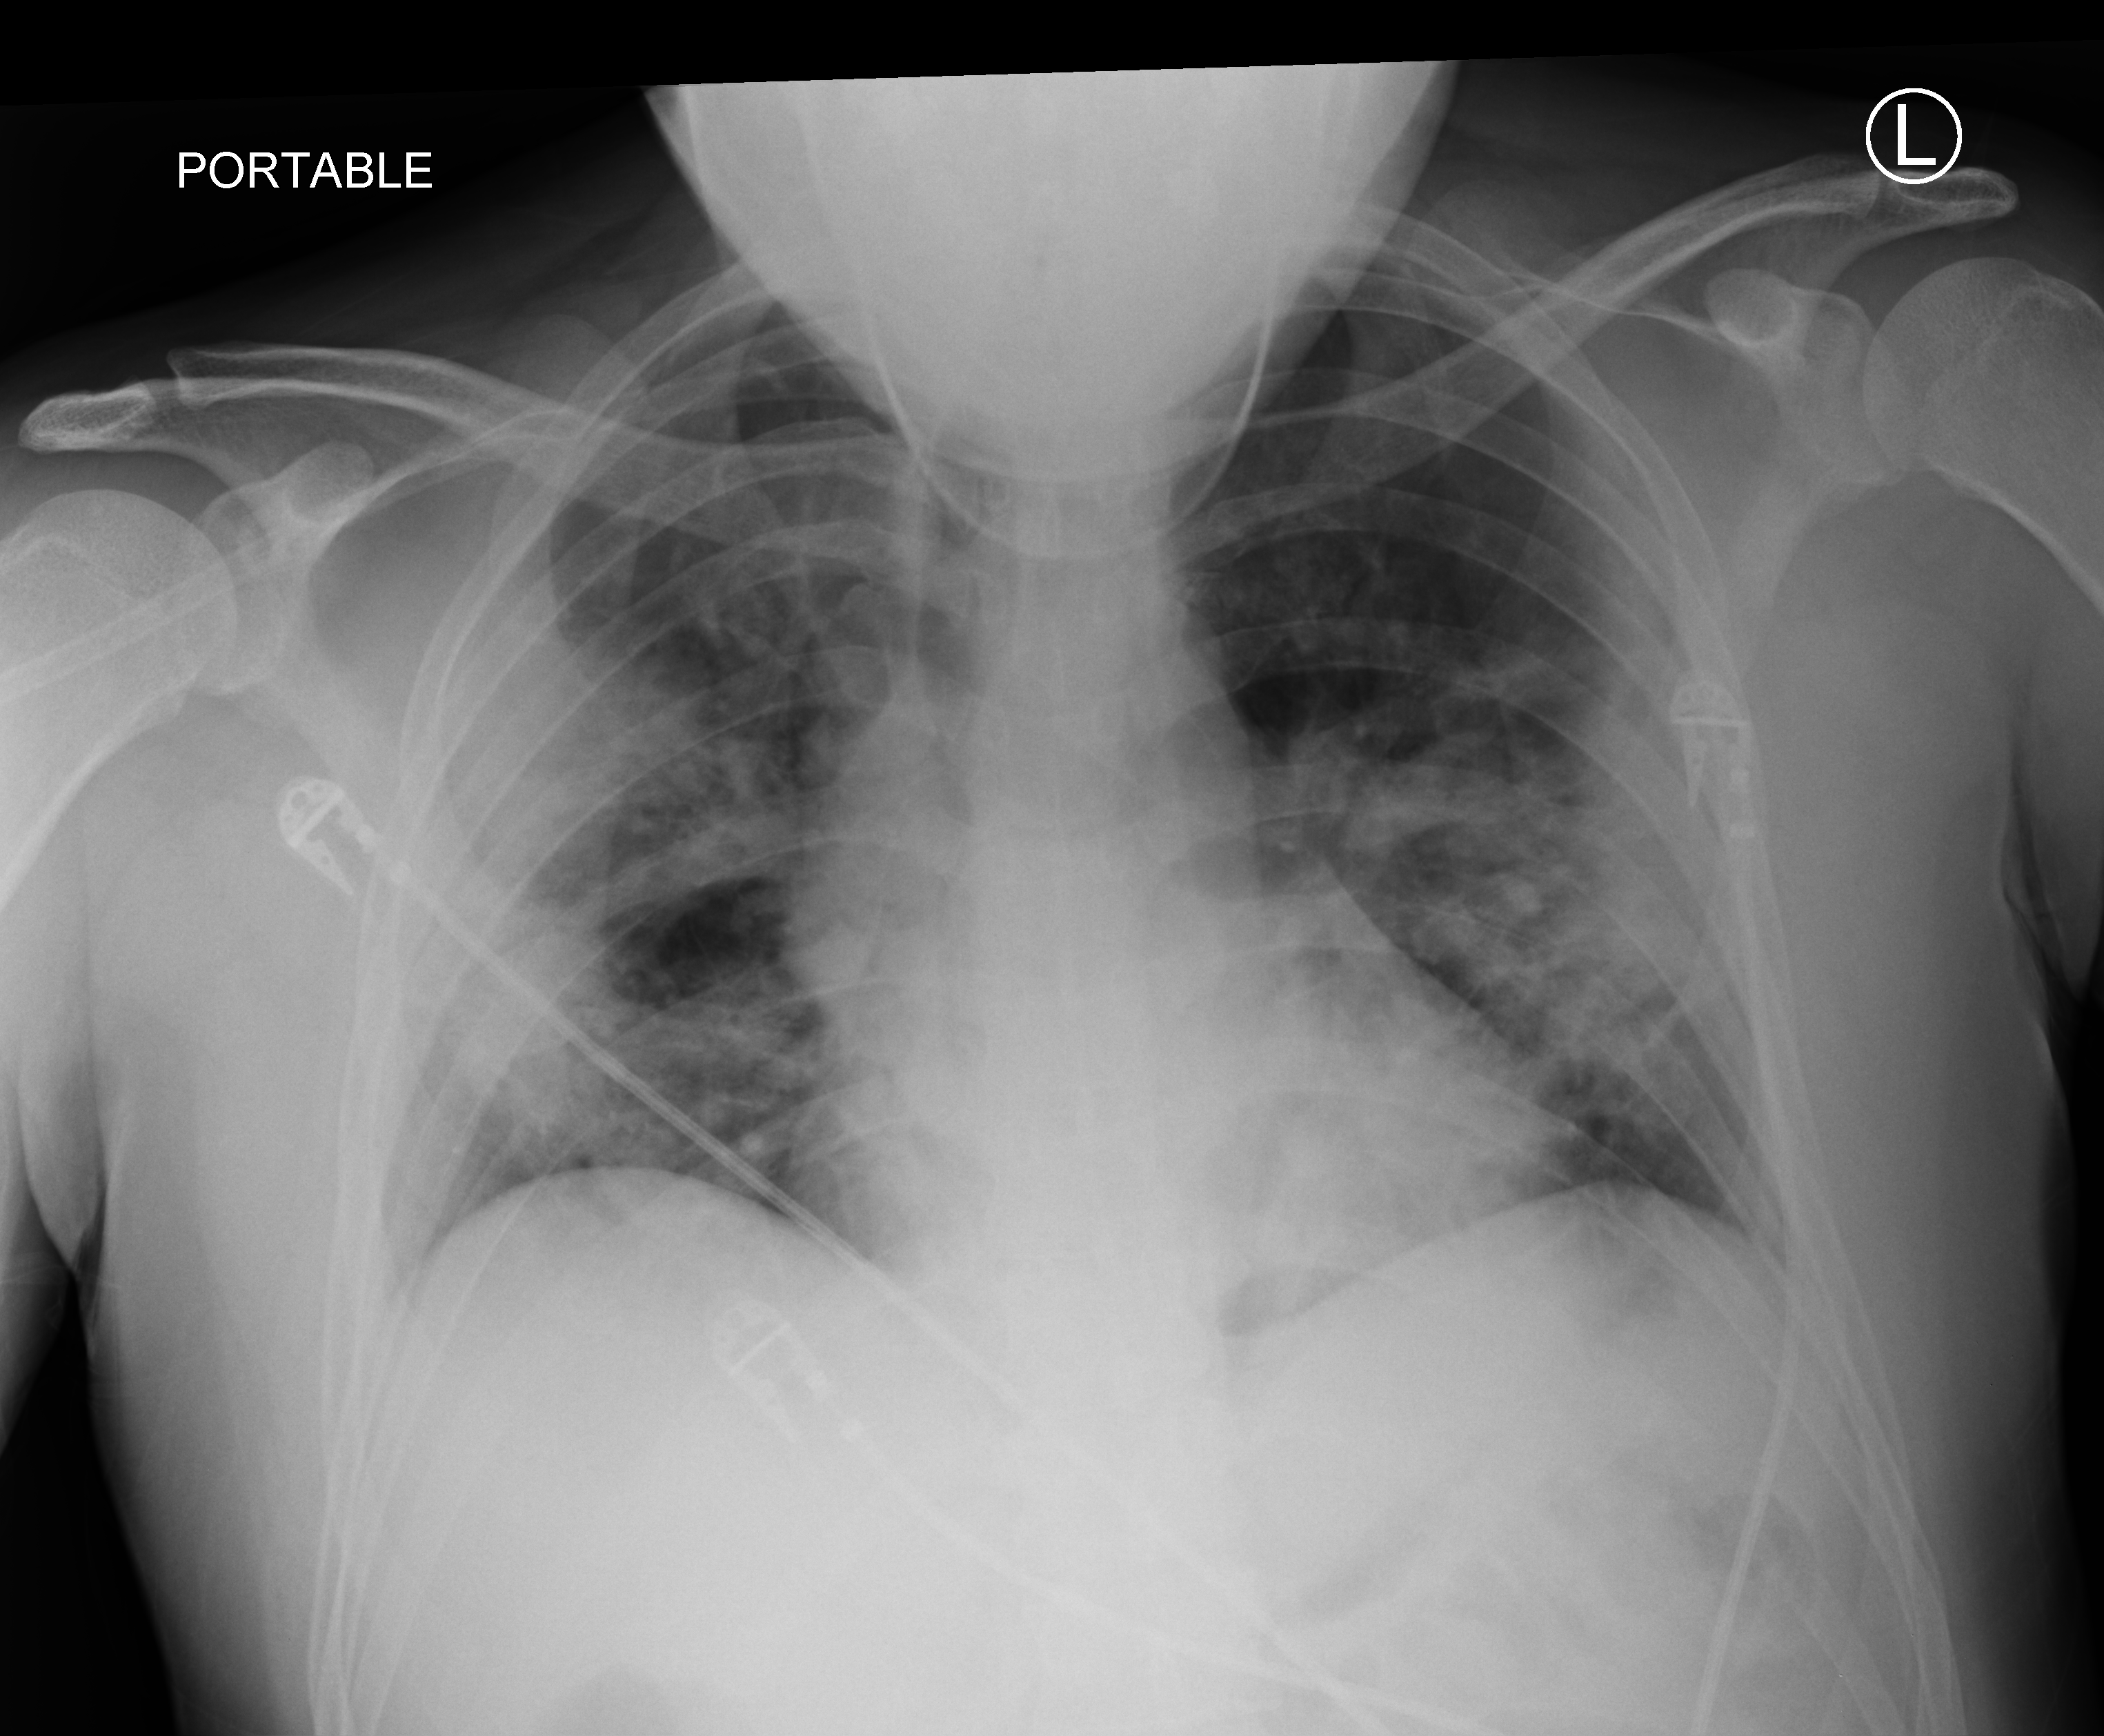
Chest X-ray, frontal view.
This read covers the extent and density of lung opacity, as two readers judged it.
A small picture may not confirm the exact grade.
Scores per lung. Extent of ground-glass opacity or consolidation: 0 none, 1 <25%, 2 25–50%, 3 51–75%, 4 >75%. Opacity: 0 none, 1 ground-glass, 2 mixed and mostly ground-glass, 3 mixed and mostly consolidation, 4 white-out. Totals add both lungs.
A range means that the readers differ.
Right lung extent 3, opacity 3; left lung extent 3, opacity 3. Mean totals: extent 6 of 8, opacity 6 of 8.